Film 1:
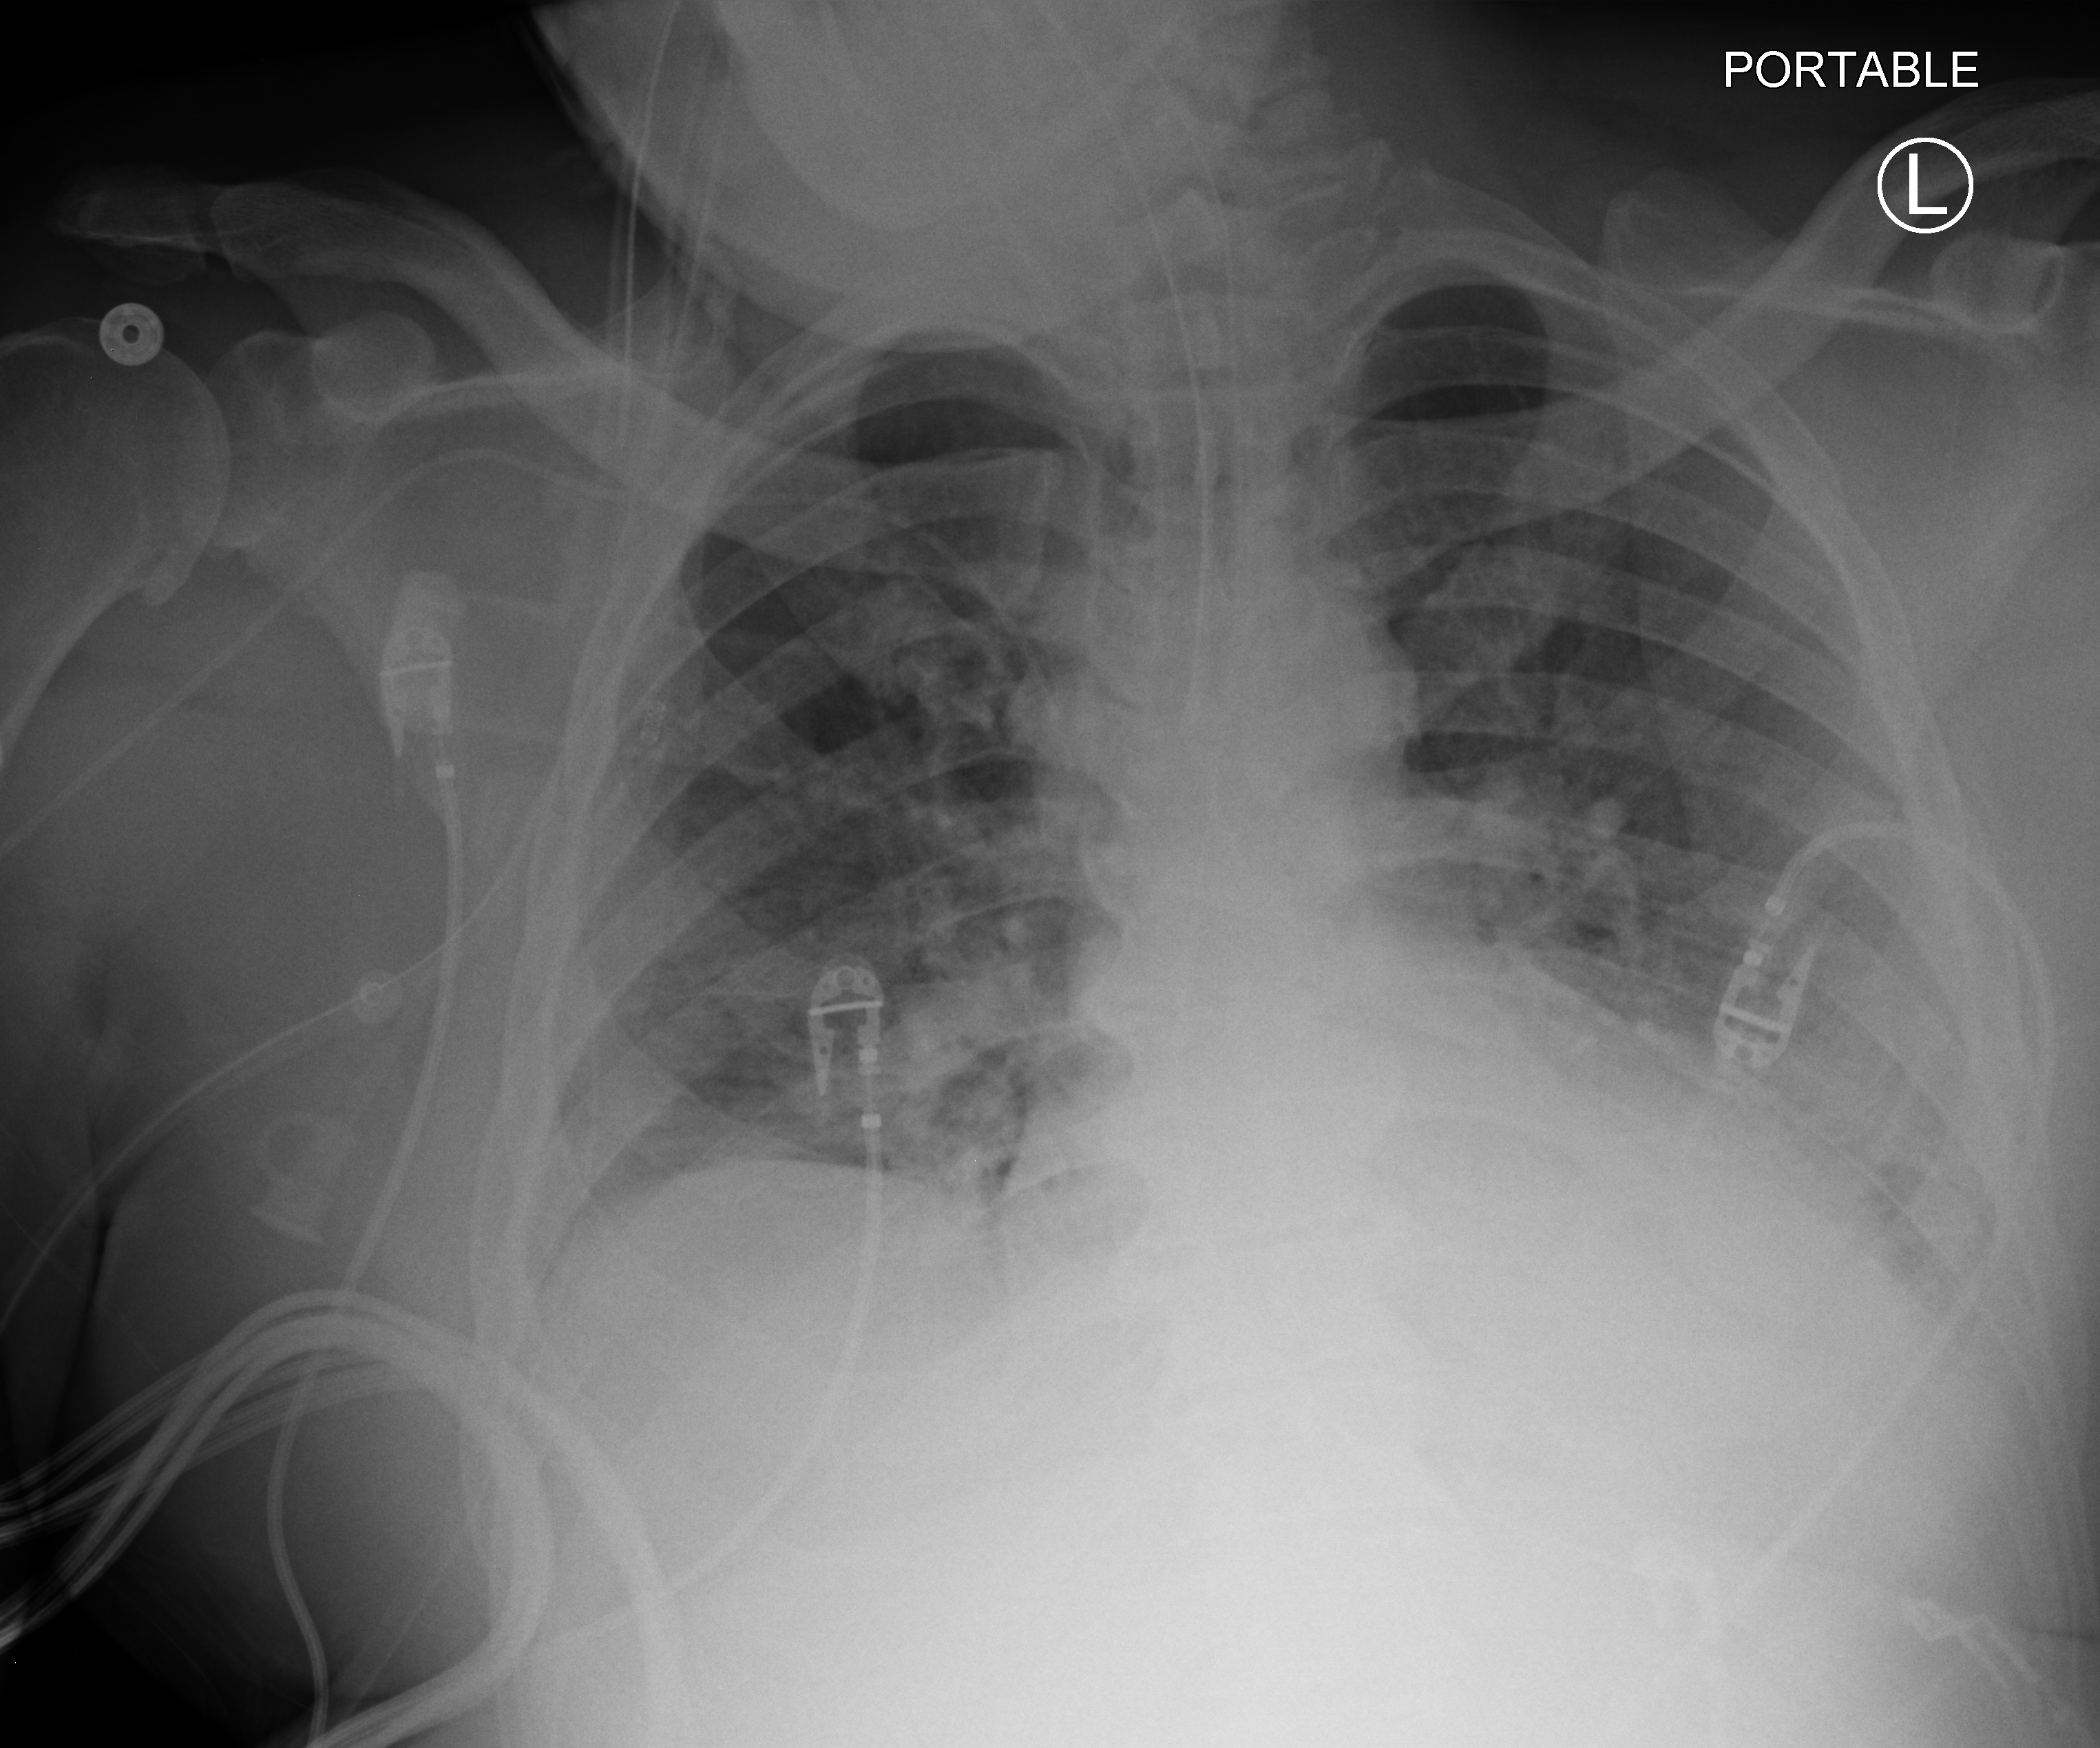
Frontal chest film.
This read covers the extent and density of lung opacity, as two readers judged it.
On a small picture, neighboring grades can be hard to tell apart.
Right lung: one reader saw mixed opacity, mostly consolidation, involving 25–50%; the other saw mixed opacity, mostly ground-glass, involving 25–50%. Left lung: one reader saw mixed opacity, mostly consolidation, involving 25–50%; the other saw mixed opacity, mostly ground-glass, involving 25–50%.
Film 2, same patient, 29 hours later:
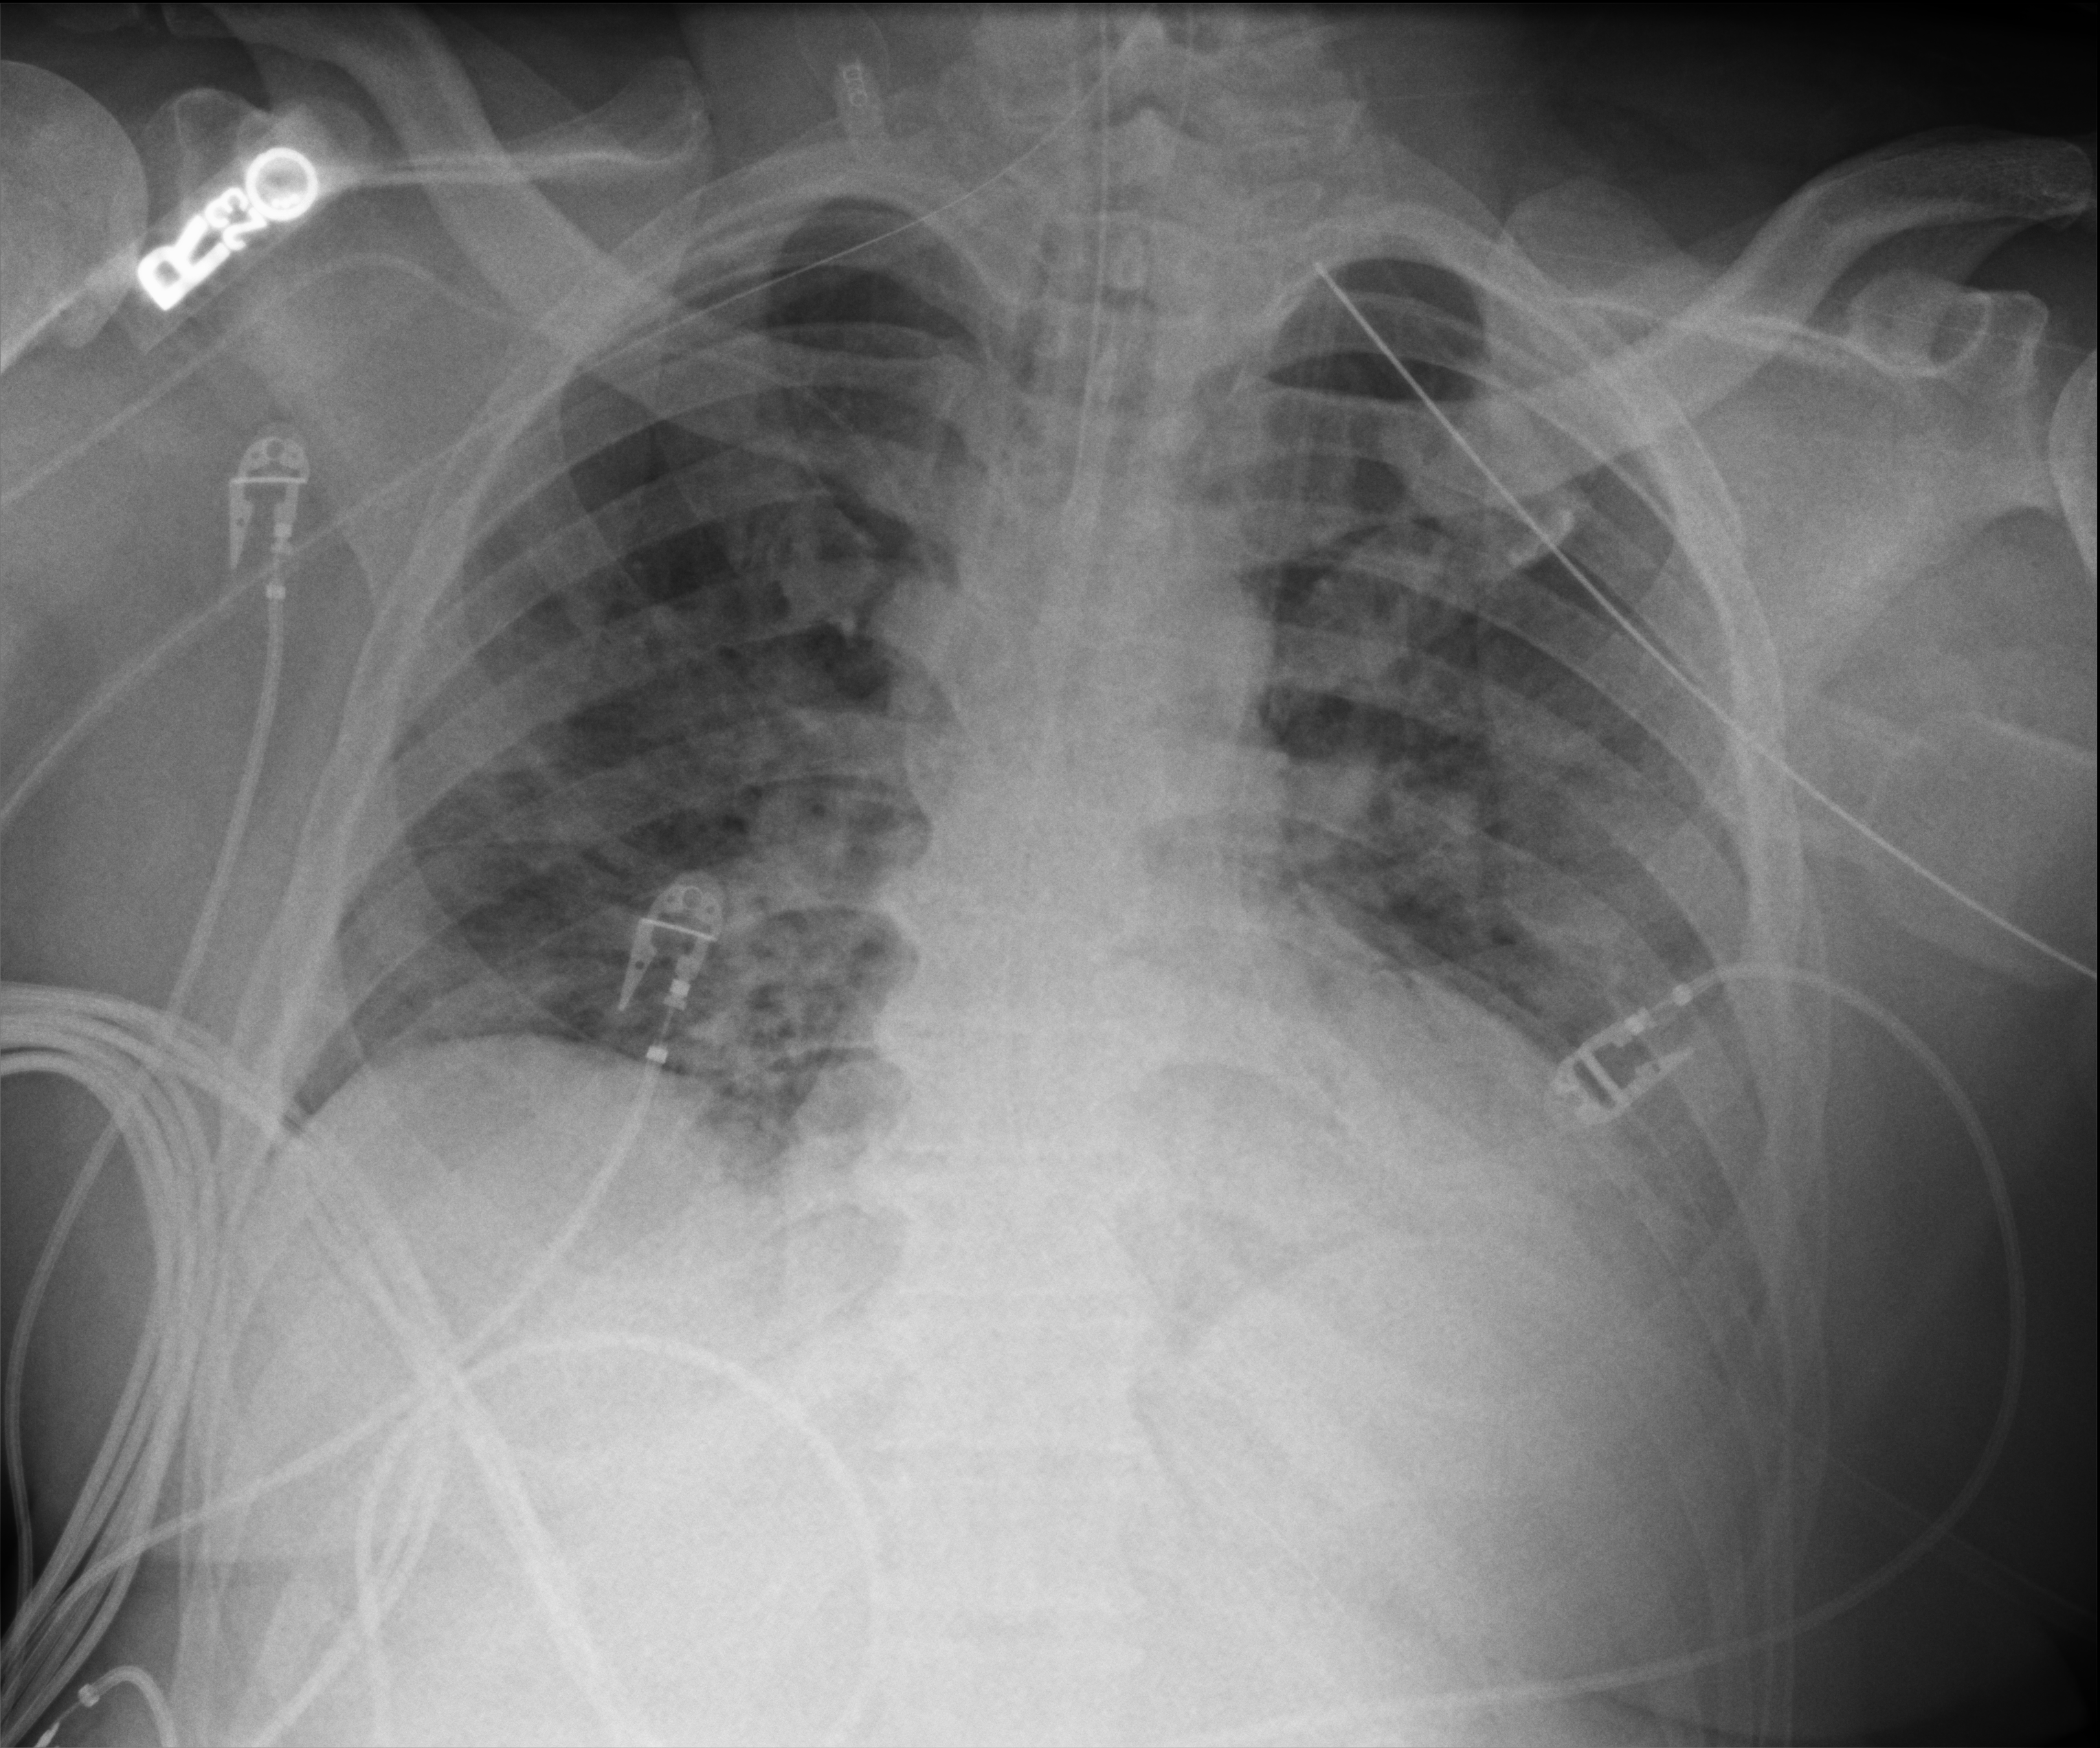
Right lung: one reader saw mixed opacity, mostly ground-glass, involving 25–50%; the other saw ground-glass opacity, involving 25–50%. Left lung: one reader saw mixed opacity, mostly ground-glass, involving 25–50%; the other saw ground-glass opacity, involving 51–75%.
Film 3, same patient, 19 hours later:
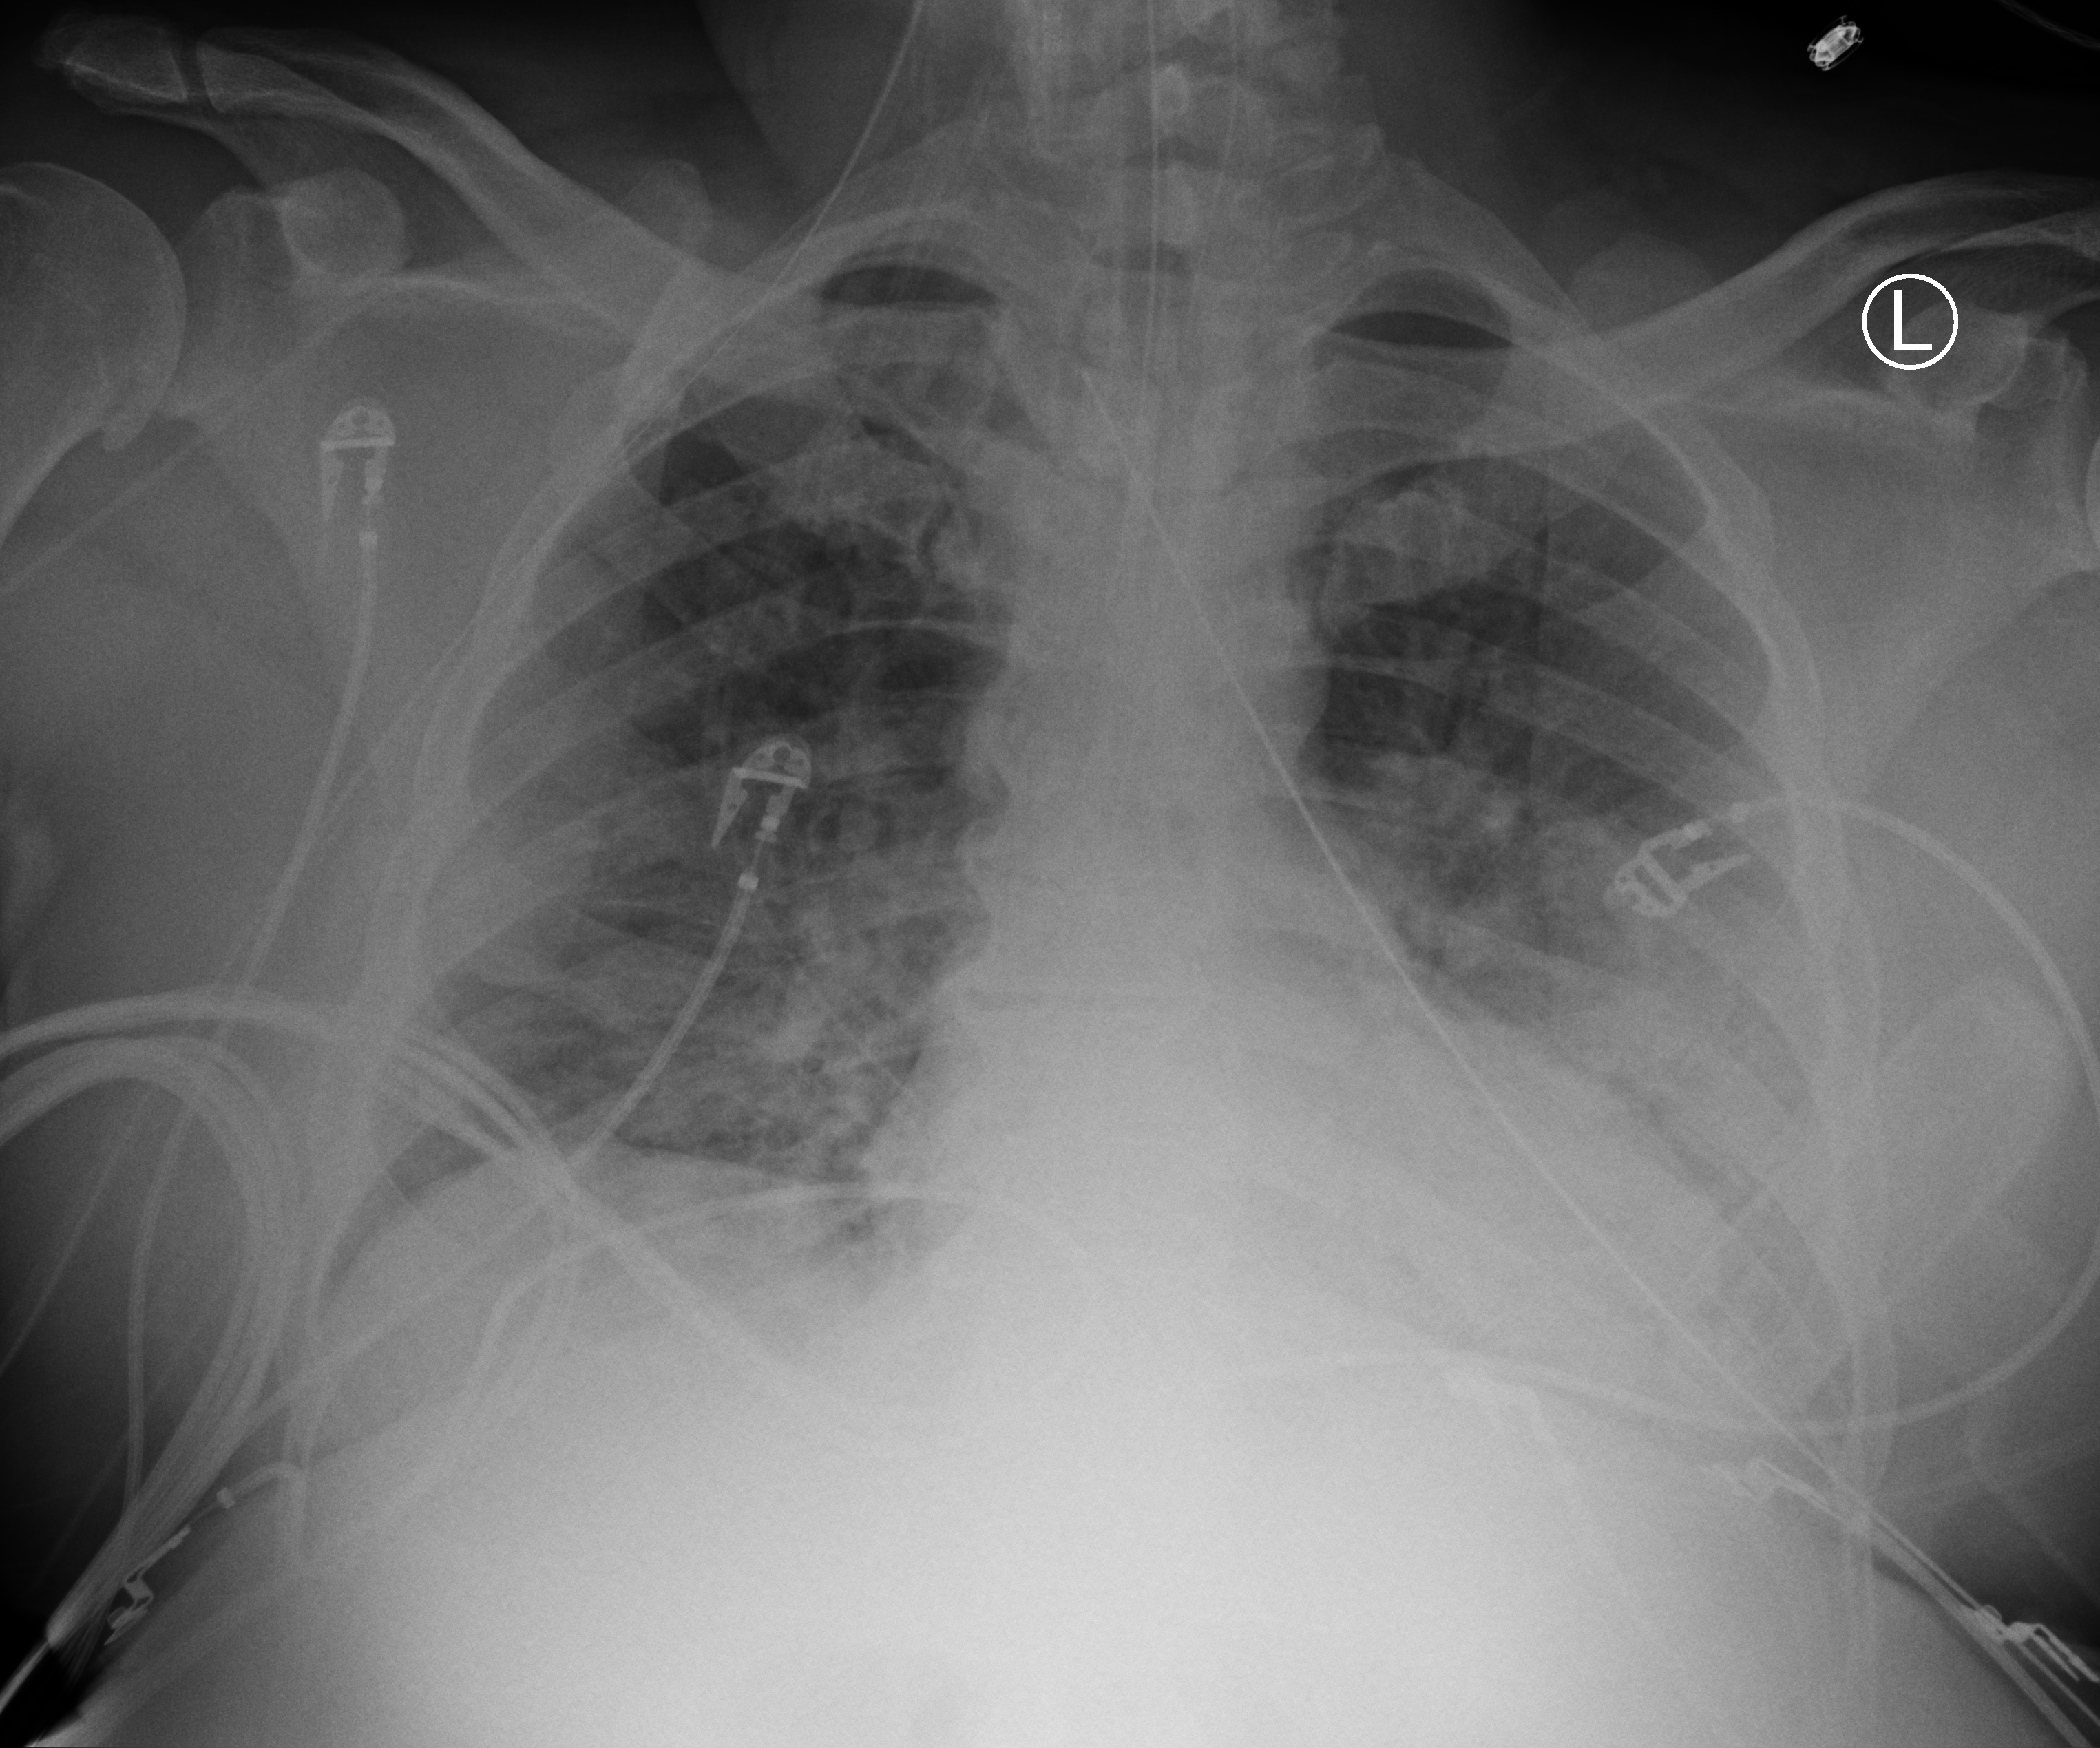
Right lung: mixed opacity, mostly ground-glass, involving 25–75% (readers differ). Left lung: mixed opacity, mostly consolidation, involving 25–75% (readers differ).
From the first film to the last, mean total extent rose from 4 to 5 of 8.